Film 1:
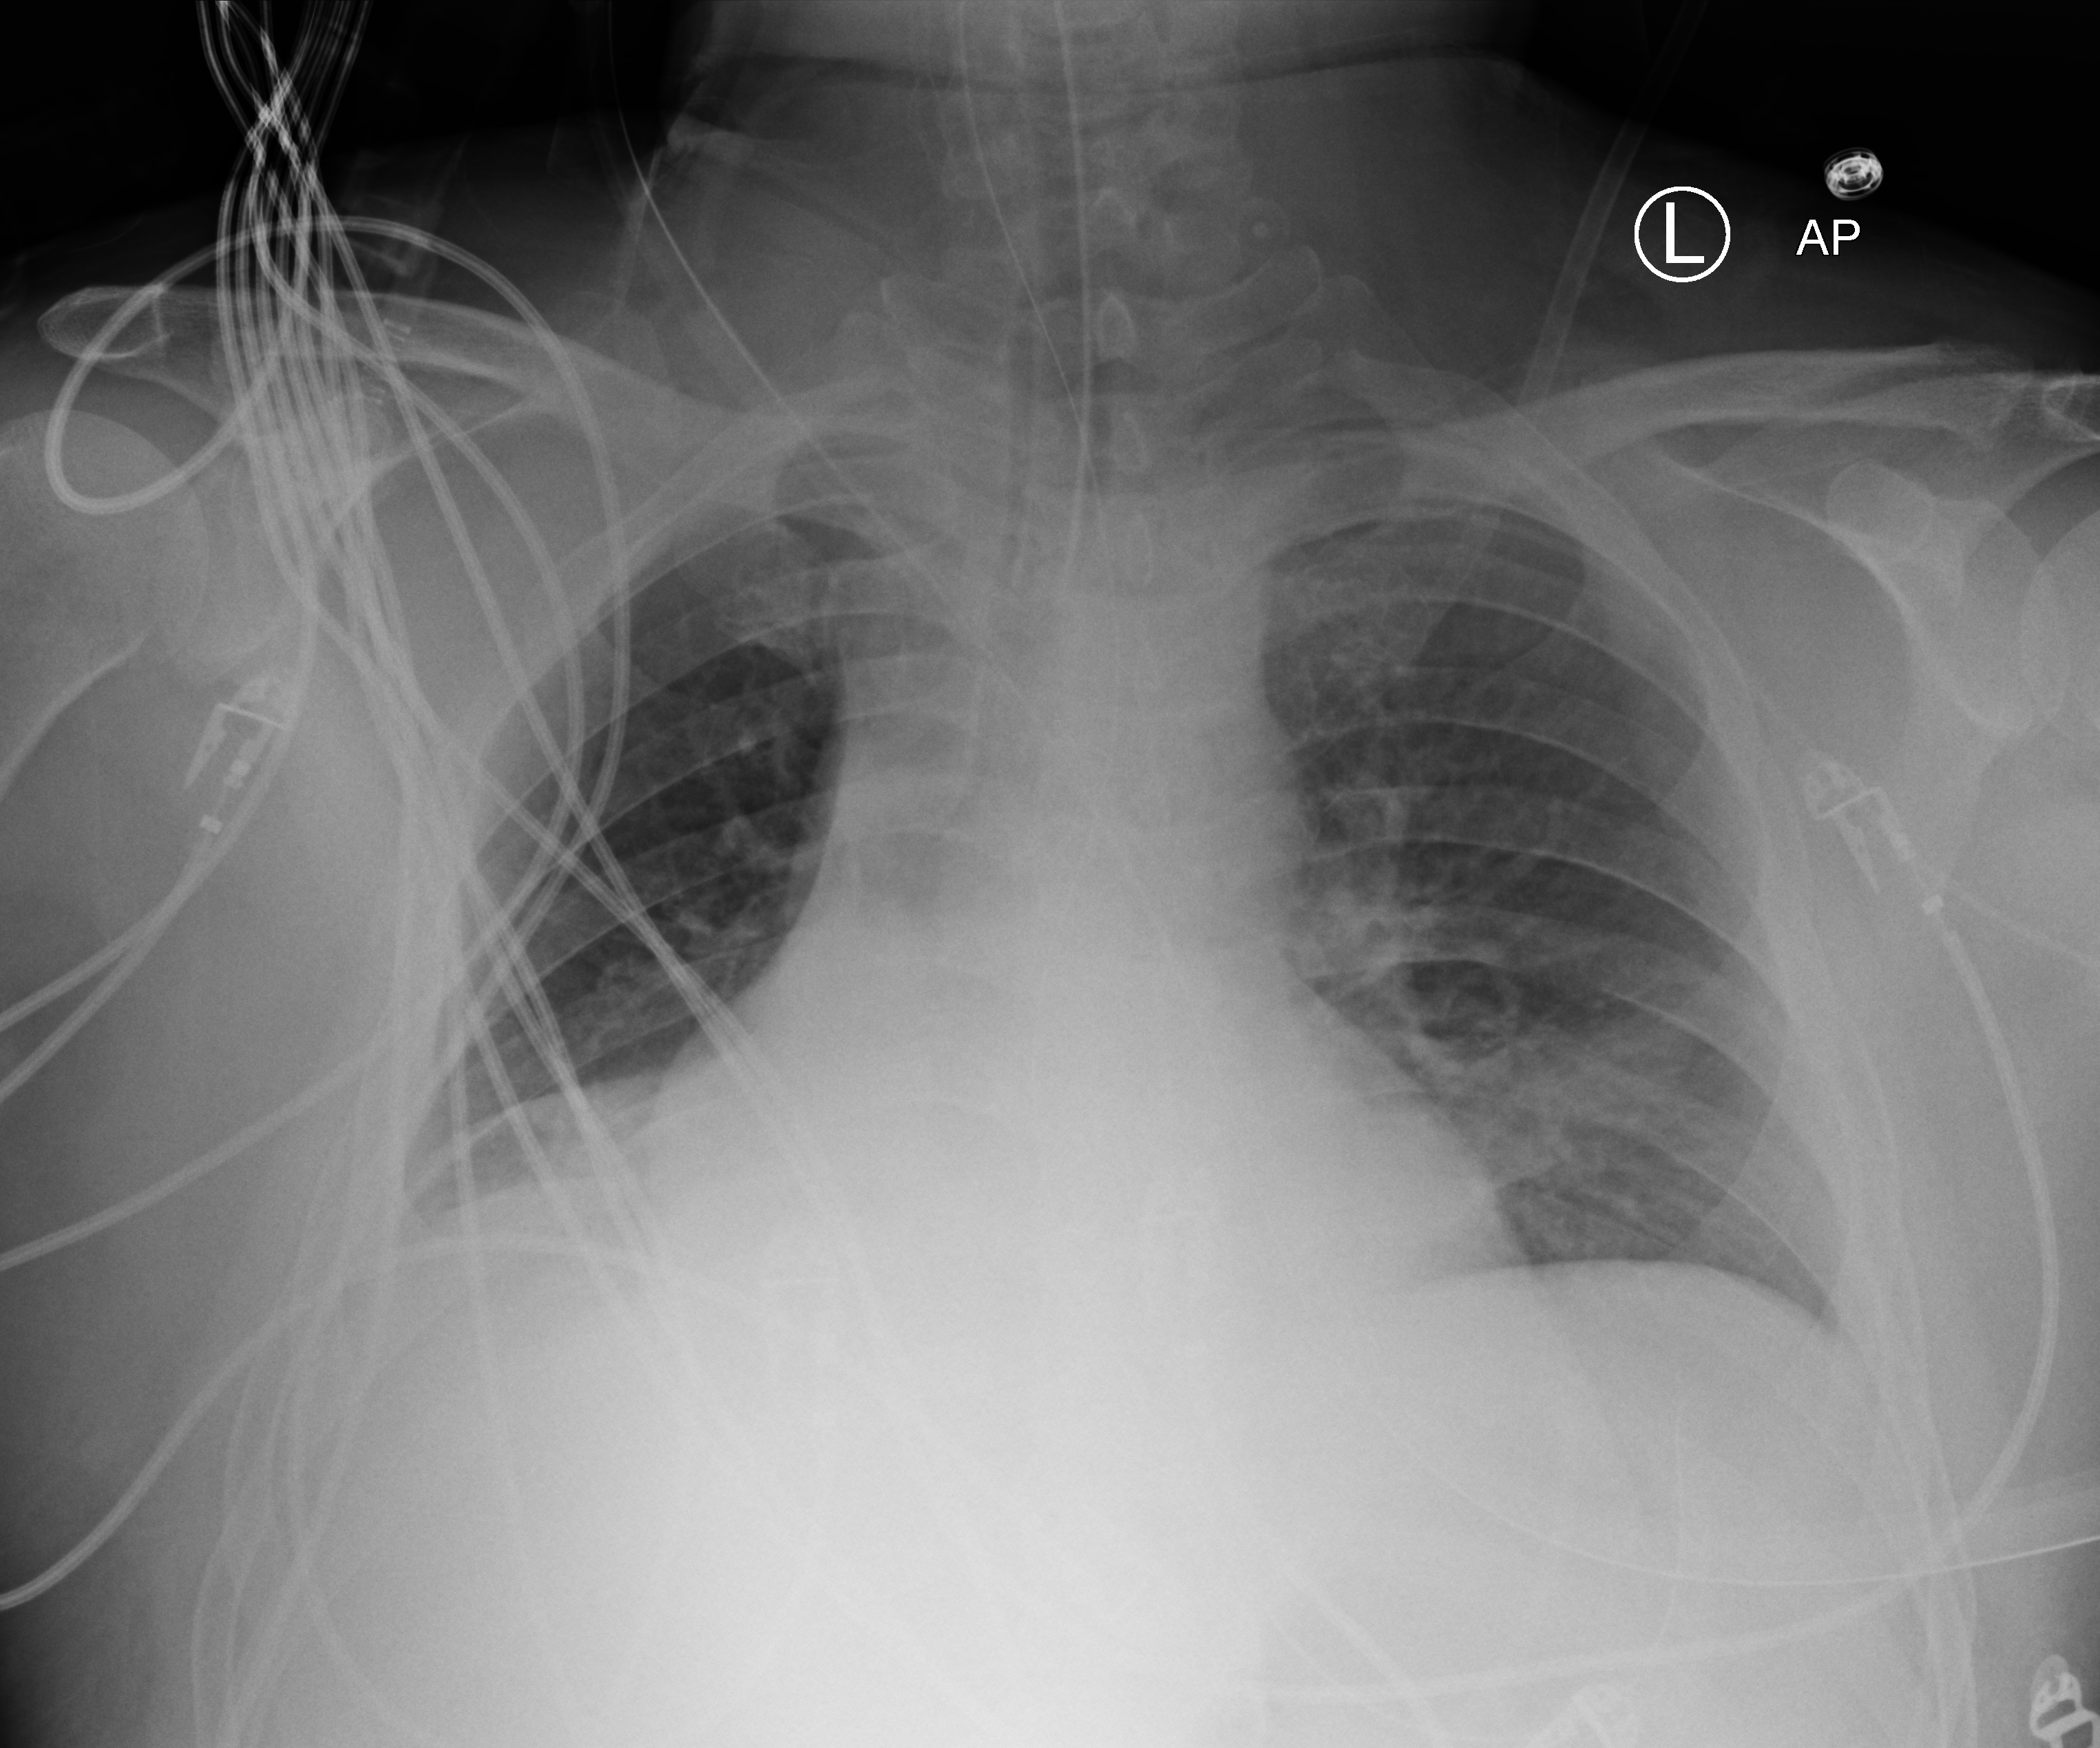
Frontal chest radiograph.
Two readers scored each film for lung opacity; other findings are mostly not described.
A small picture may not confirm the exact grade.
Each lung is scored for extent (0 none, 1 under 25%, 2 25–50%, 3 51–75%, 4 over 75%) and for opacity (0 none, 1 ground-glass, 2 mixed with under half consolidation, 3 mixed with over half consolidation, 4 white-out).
Reader 1: extent right 1, left 2 (total 3); opacity right 1, left 1 (total 2).
Reader 2: extent right 1, left 2 (total 3); opacity right 2, left 2 (total 4).
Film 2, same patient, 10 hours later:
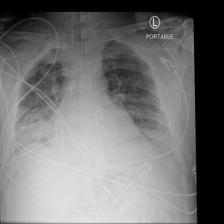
Reader 1: extent right 3, left 2 (total 5); opacity right 3, left 1 (total 4).
Reader 2: extent right 3, left 3 (total 6); opacity right 3, left 2 (total 5).
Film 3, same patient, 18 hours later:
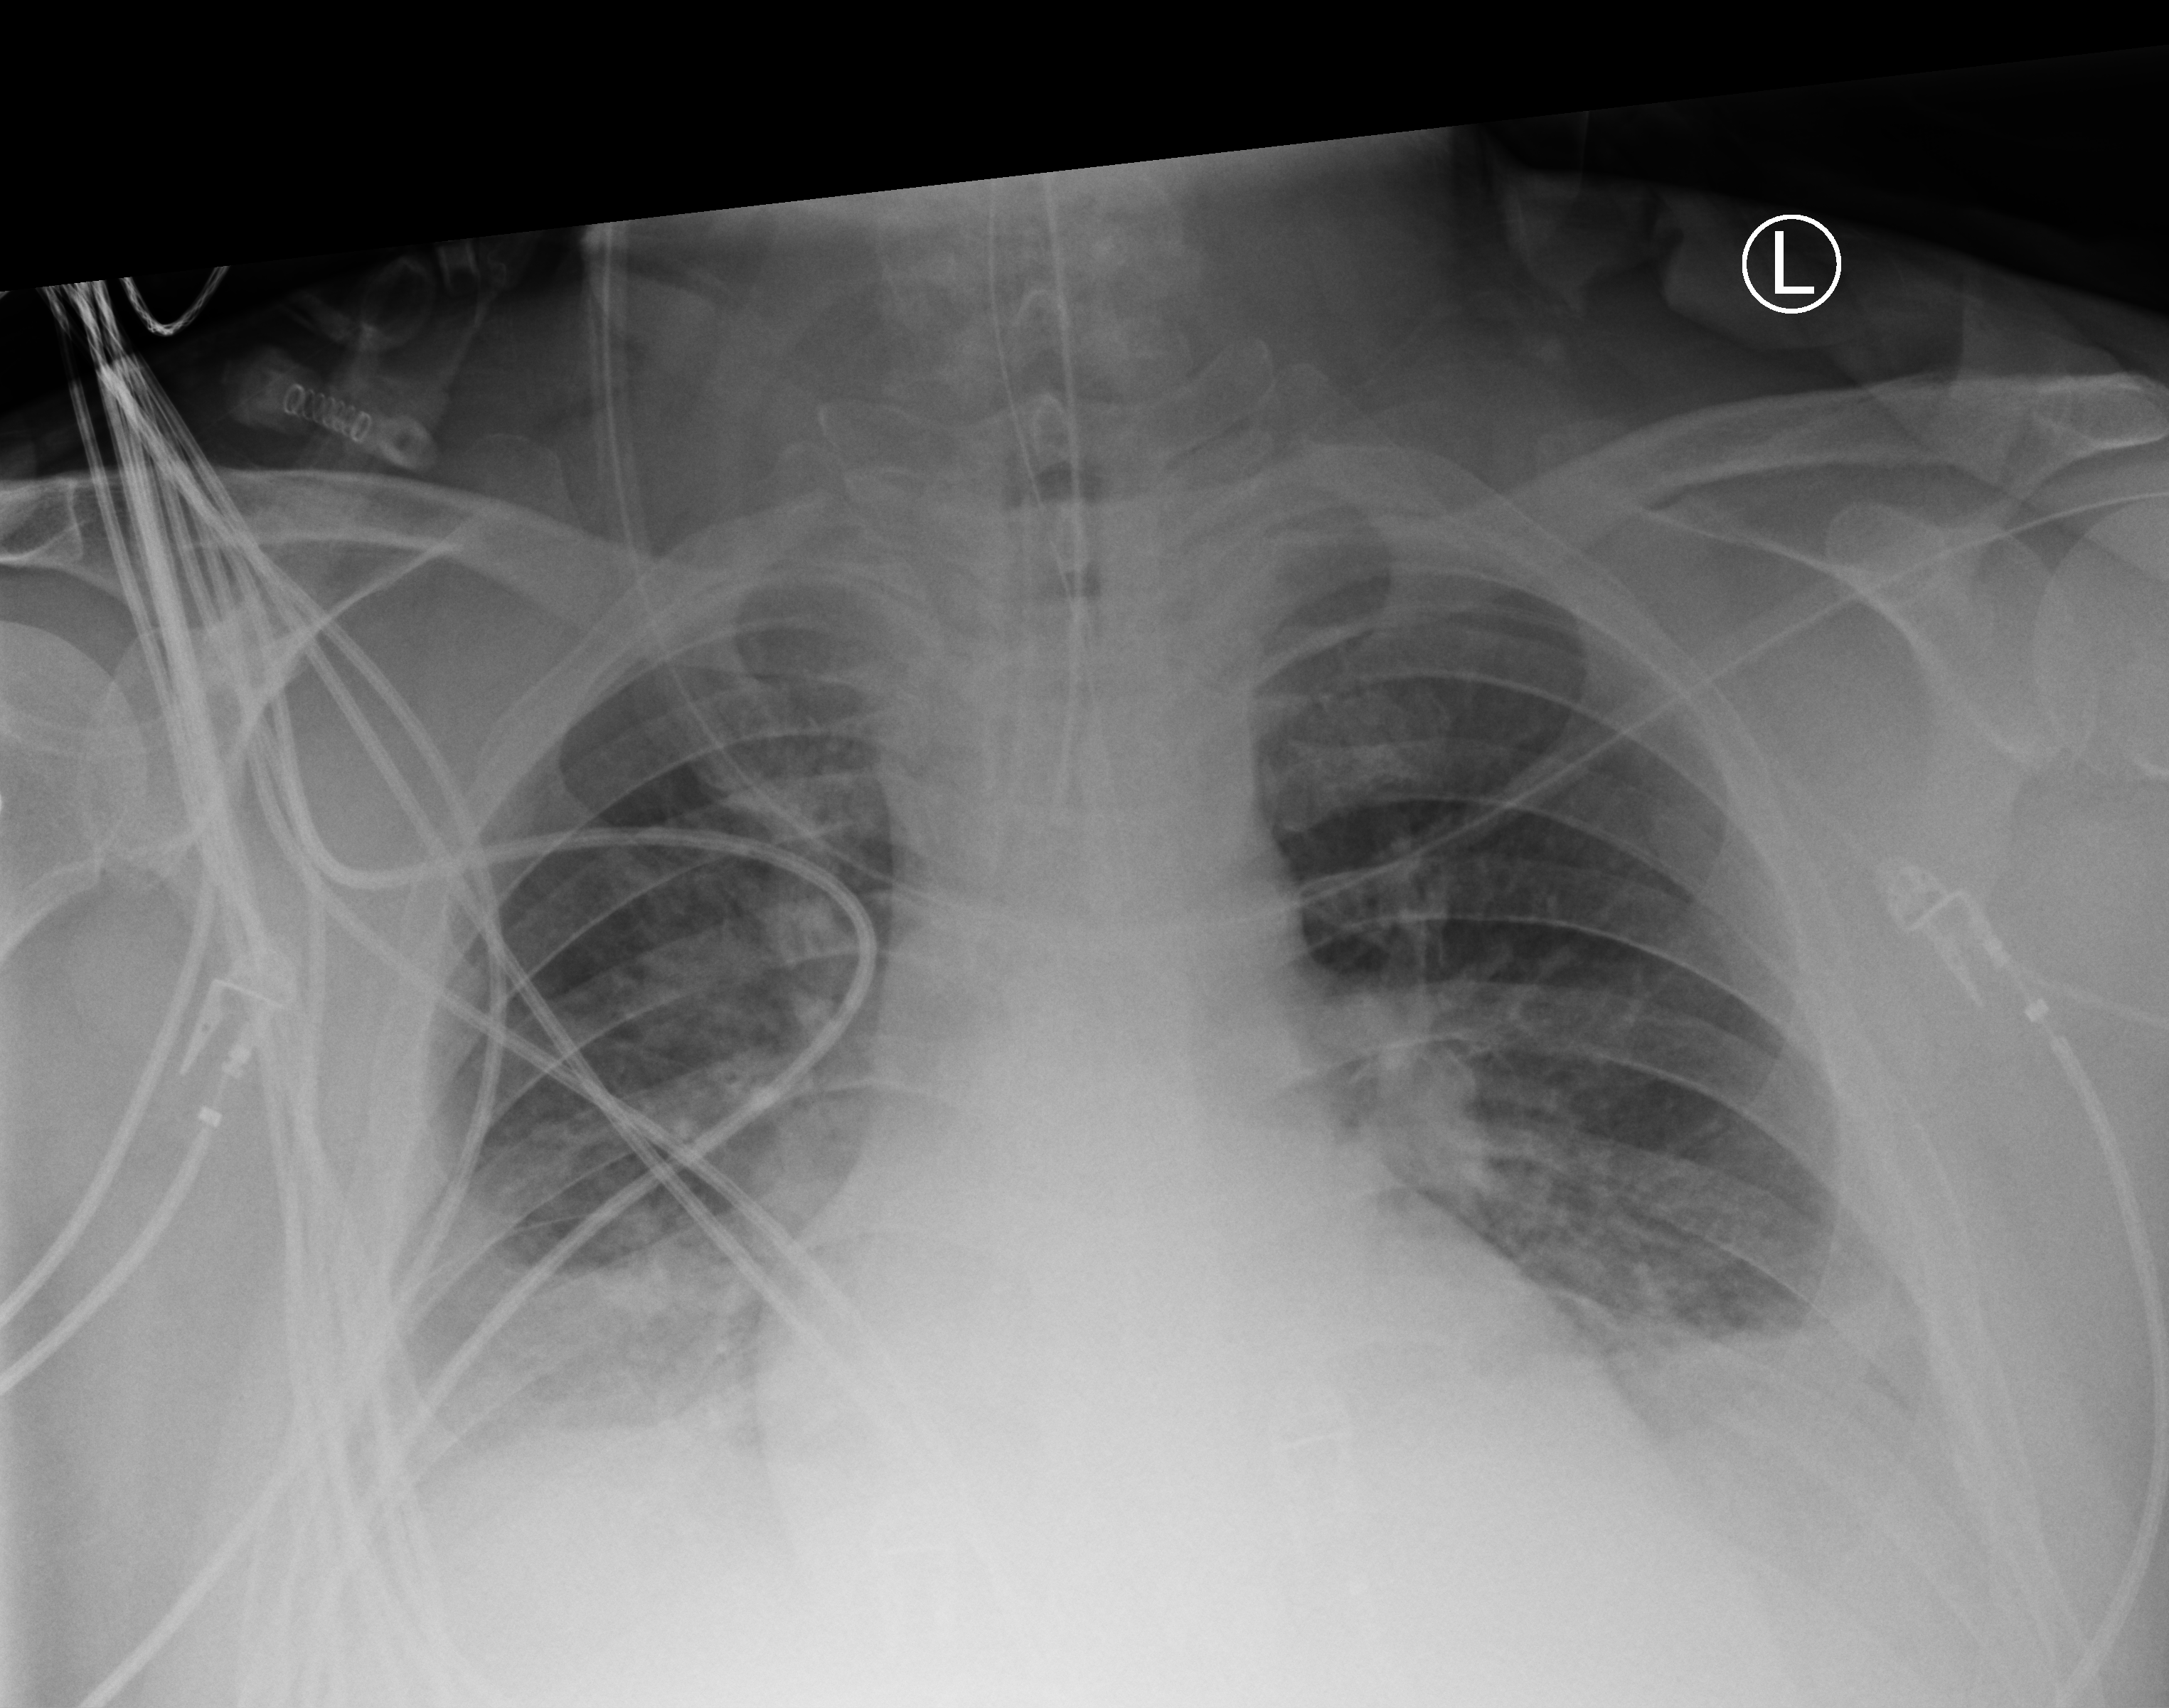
Reader 1: extent right 3, left 2 (total 5); opacity right 2, left 1 (total 3).
Reader 2: extent right 3, left 2 (total 5); opacity right 2, left 2 (total 4).
Note: possible pleural effusions.
Mean total extent rose from 3 of 8 on the first film to 5 on the last.